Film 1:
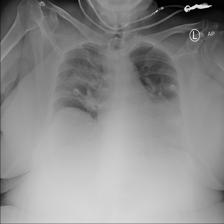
Frontal chest film.
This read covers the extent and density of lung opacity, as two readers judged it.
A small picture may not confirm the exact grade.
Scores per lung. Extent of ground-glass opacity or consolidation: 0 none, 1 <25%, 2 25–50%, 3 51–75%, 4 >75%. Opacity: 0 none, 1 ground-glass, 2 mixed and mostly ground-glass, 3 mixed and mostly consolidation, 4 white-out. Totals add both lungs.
{"reads": [{"right_extent": 3, "right_opacity": 2, "left_extent": 2, "left_opacity": 2}, {"right_extent": 2, "right_opacity": 3, "left_extent": 2, "left_opacity": 2}]}
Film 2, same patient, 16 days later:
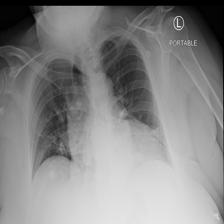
{"reads": [{"right_extent": 1, "right_opacity": 1, "left_extent": 1, "left_opacity": 1}, {"right_extent": 1, "right_opacity": 2, "left_extent": 1, "left_opacity": 2}]}
From the first film to the last, mean total extent fell from 4.5 to 2 of 8.